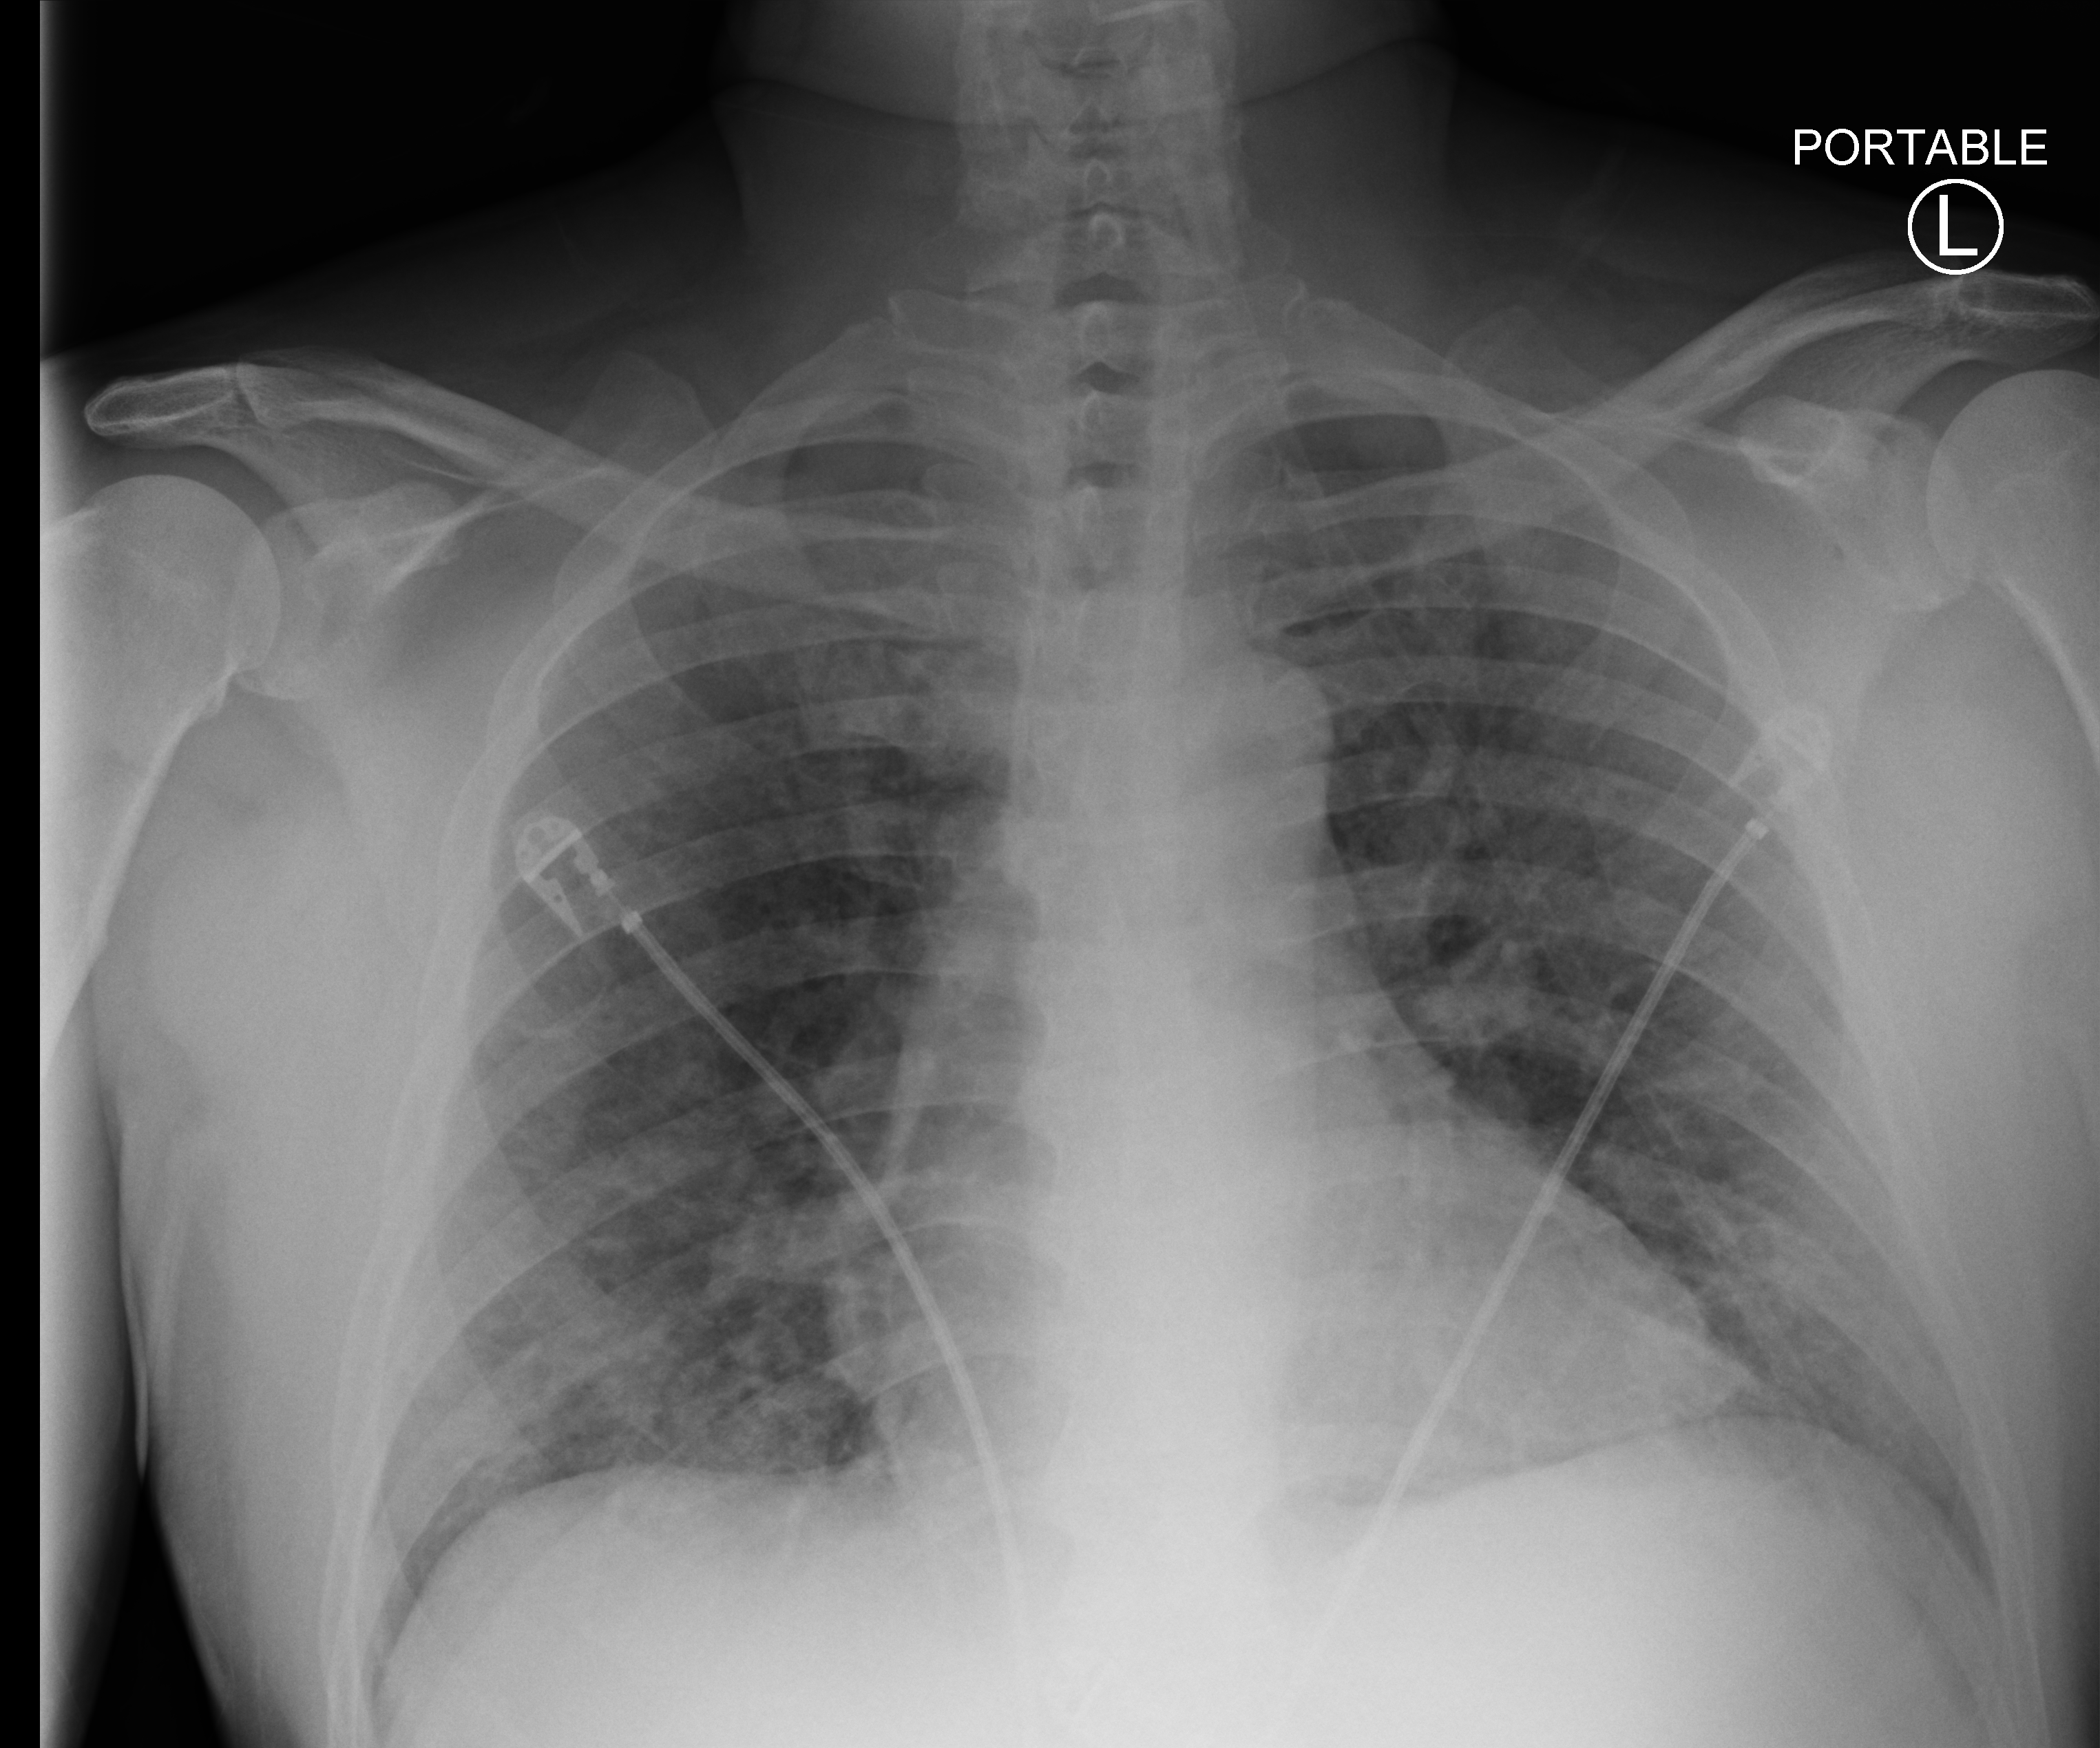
Chest X-ray, frontal view.
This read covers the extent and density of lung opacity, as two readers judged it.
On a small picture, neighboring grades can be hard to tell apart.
Right lung: ground-glass opacity, involving 25–75% (readers differ). Left lung: ground-glass opacity, involving 51–75%.